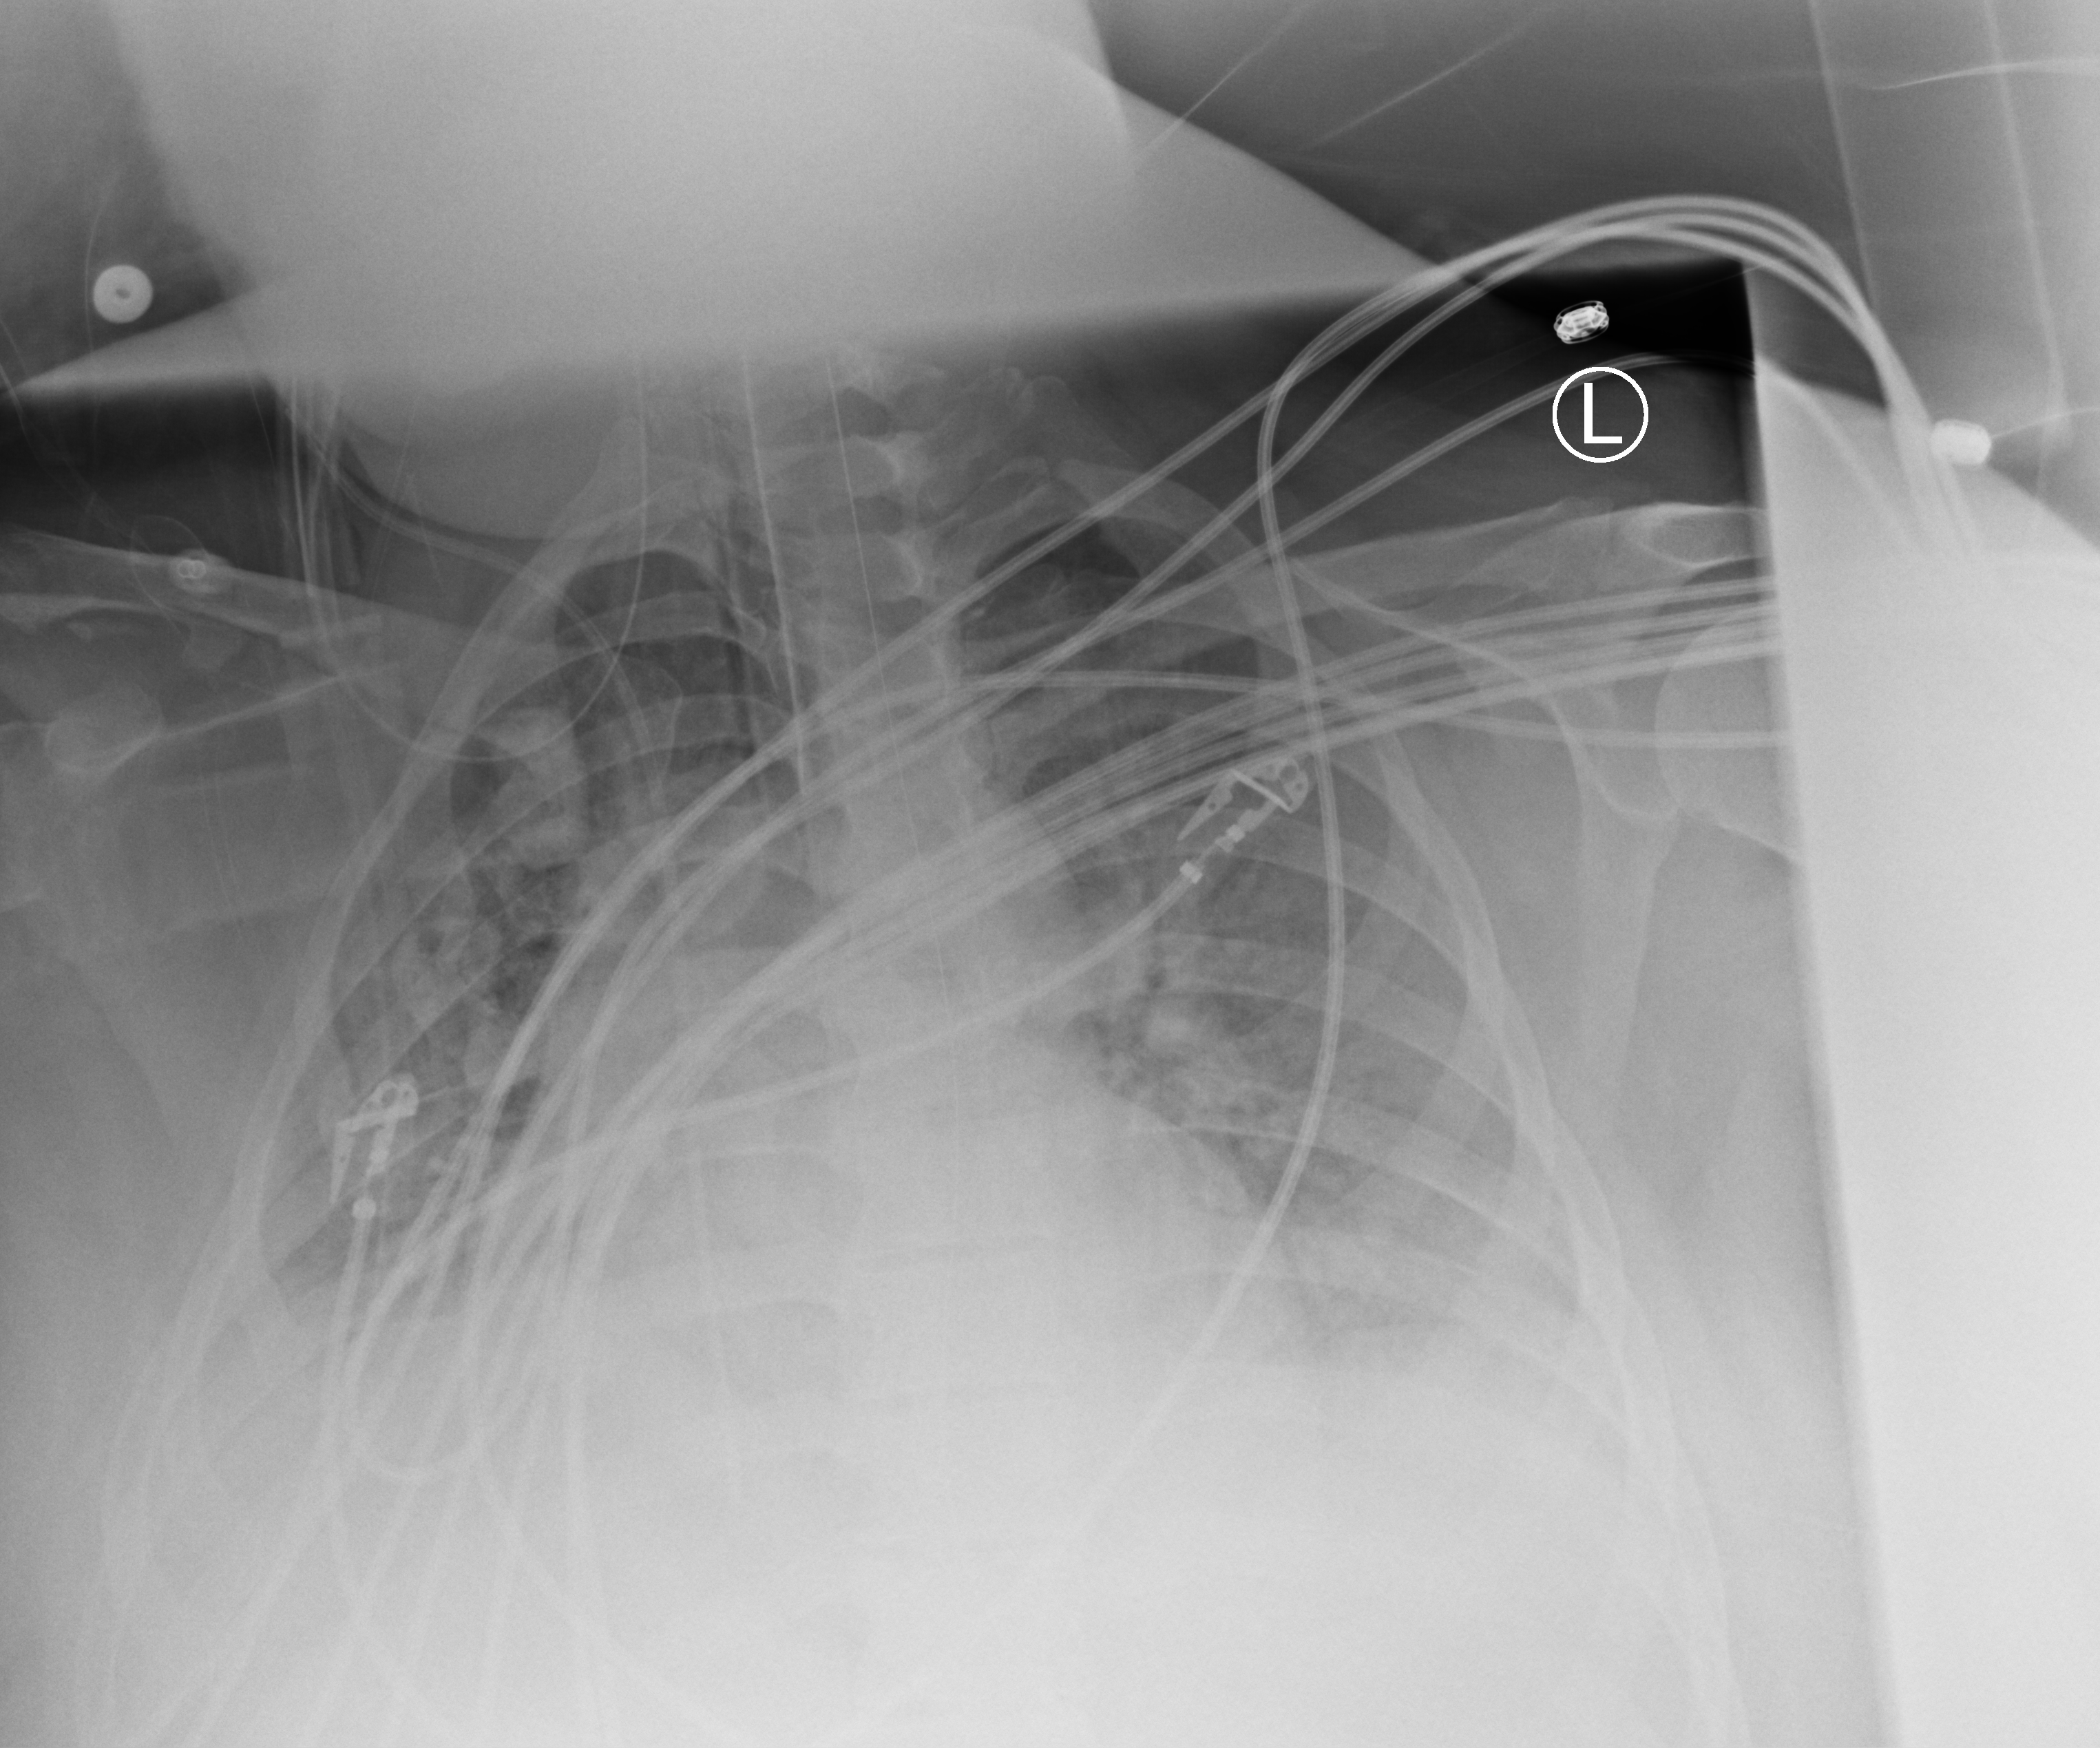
Frontal chest film.
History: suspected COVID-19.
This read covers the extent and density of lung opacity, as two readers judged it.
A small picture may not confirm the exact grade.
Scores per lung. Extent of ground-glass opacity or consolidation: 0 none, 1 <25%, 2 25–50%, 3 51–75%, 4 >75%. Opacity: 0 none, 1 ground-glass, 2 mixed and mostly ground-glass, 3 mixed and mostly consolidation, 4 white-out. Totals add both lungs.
{"reads": [{"right_extent": 4, "right_opacity": 1, "left_extent": 4, "left_opacity": 1}, {"right_extent": 3, "right_opacity": 2, "left_extent": 3, "left_opacity": 2}]}